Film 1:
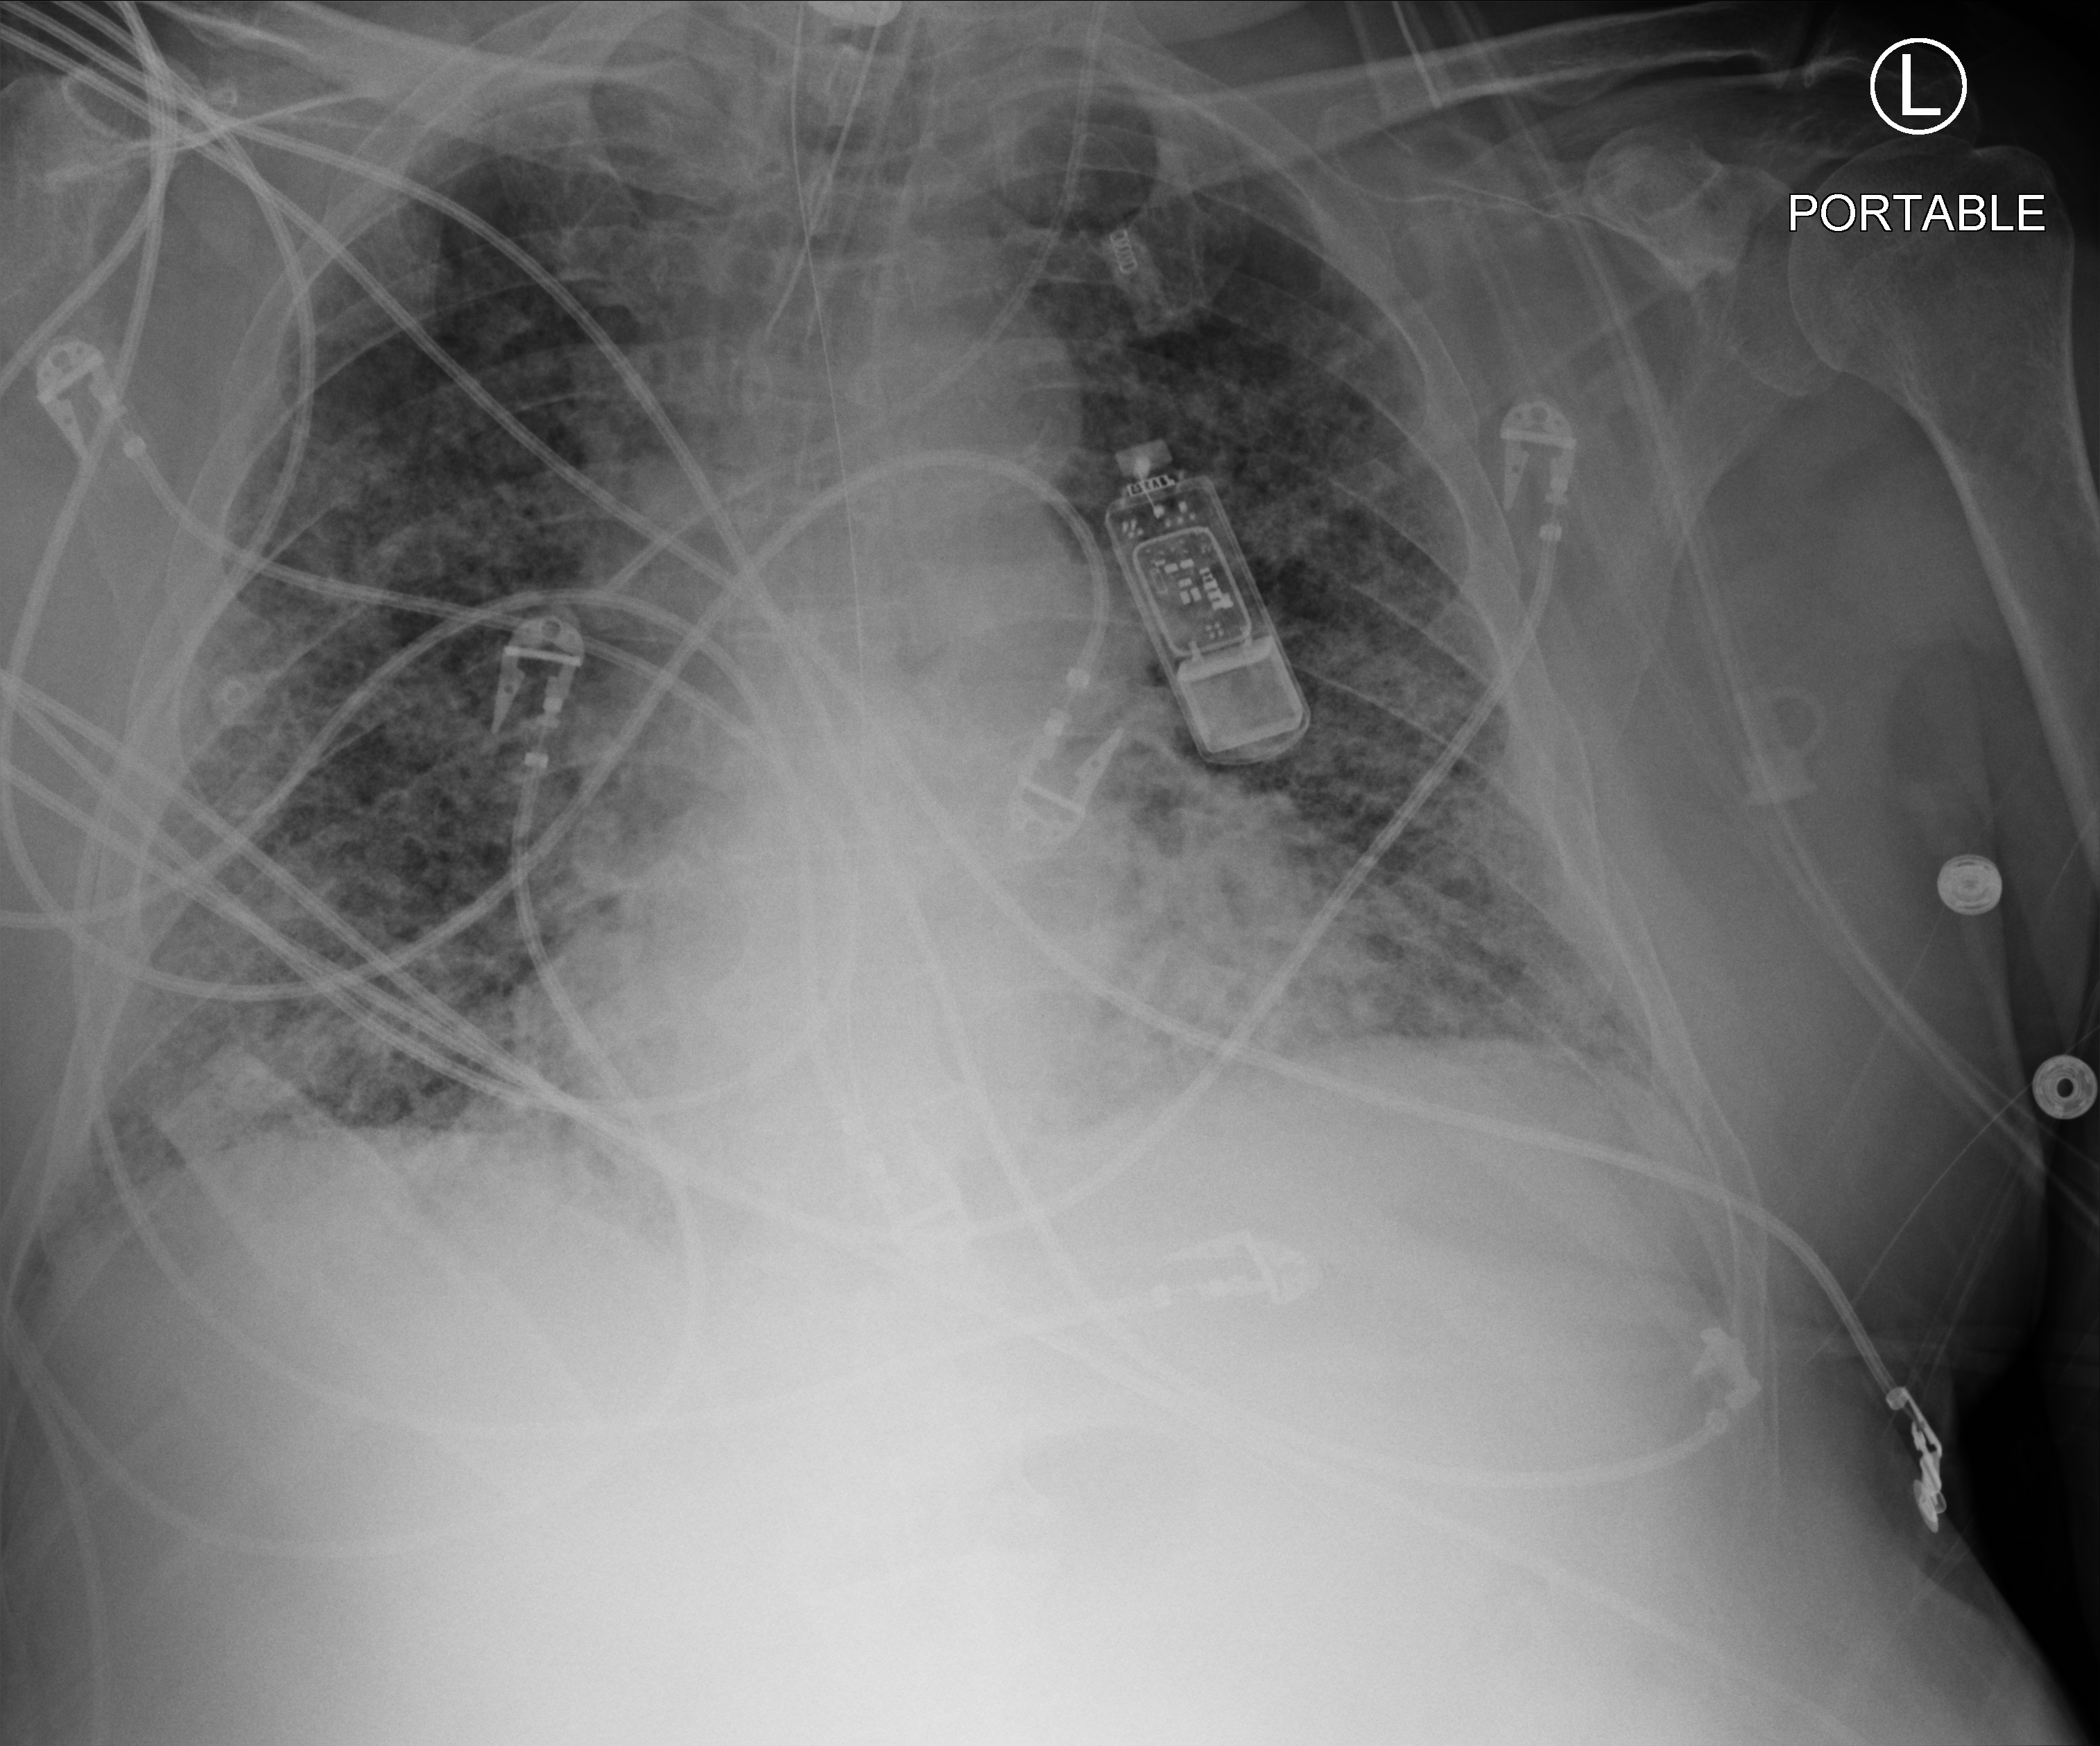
Frontal chest film.
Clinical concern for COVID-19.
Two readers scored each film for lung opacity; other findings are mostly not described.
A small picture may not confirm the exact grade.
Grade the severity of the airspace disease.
Right lung: ground-glass opacity, involving over 75%. Left lung: ground-glass opacity, involving over 75%.
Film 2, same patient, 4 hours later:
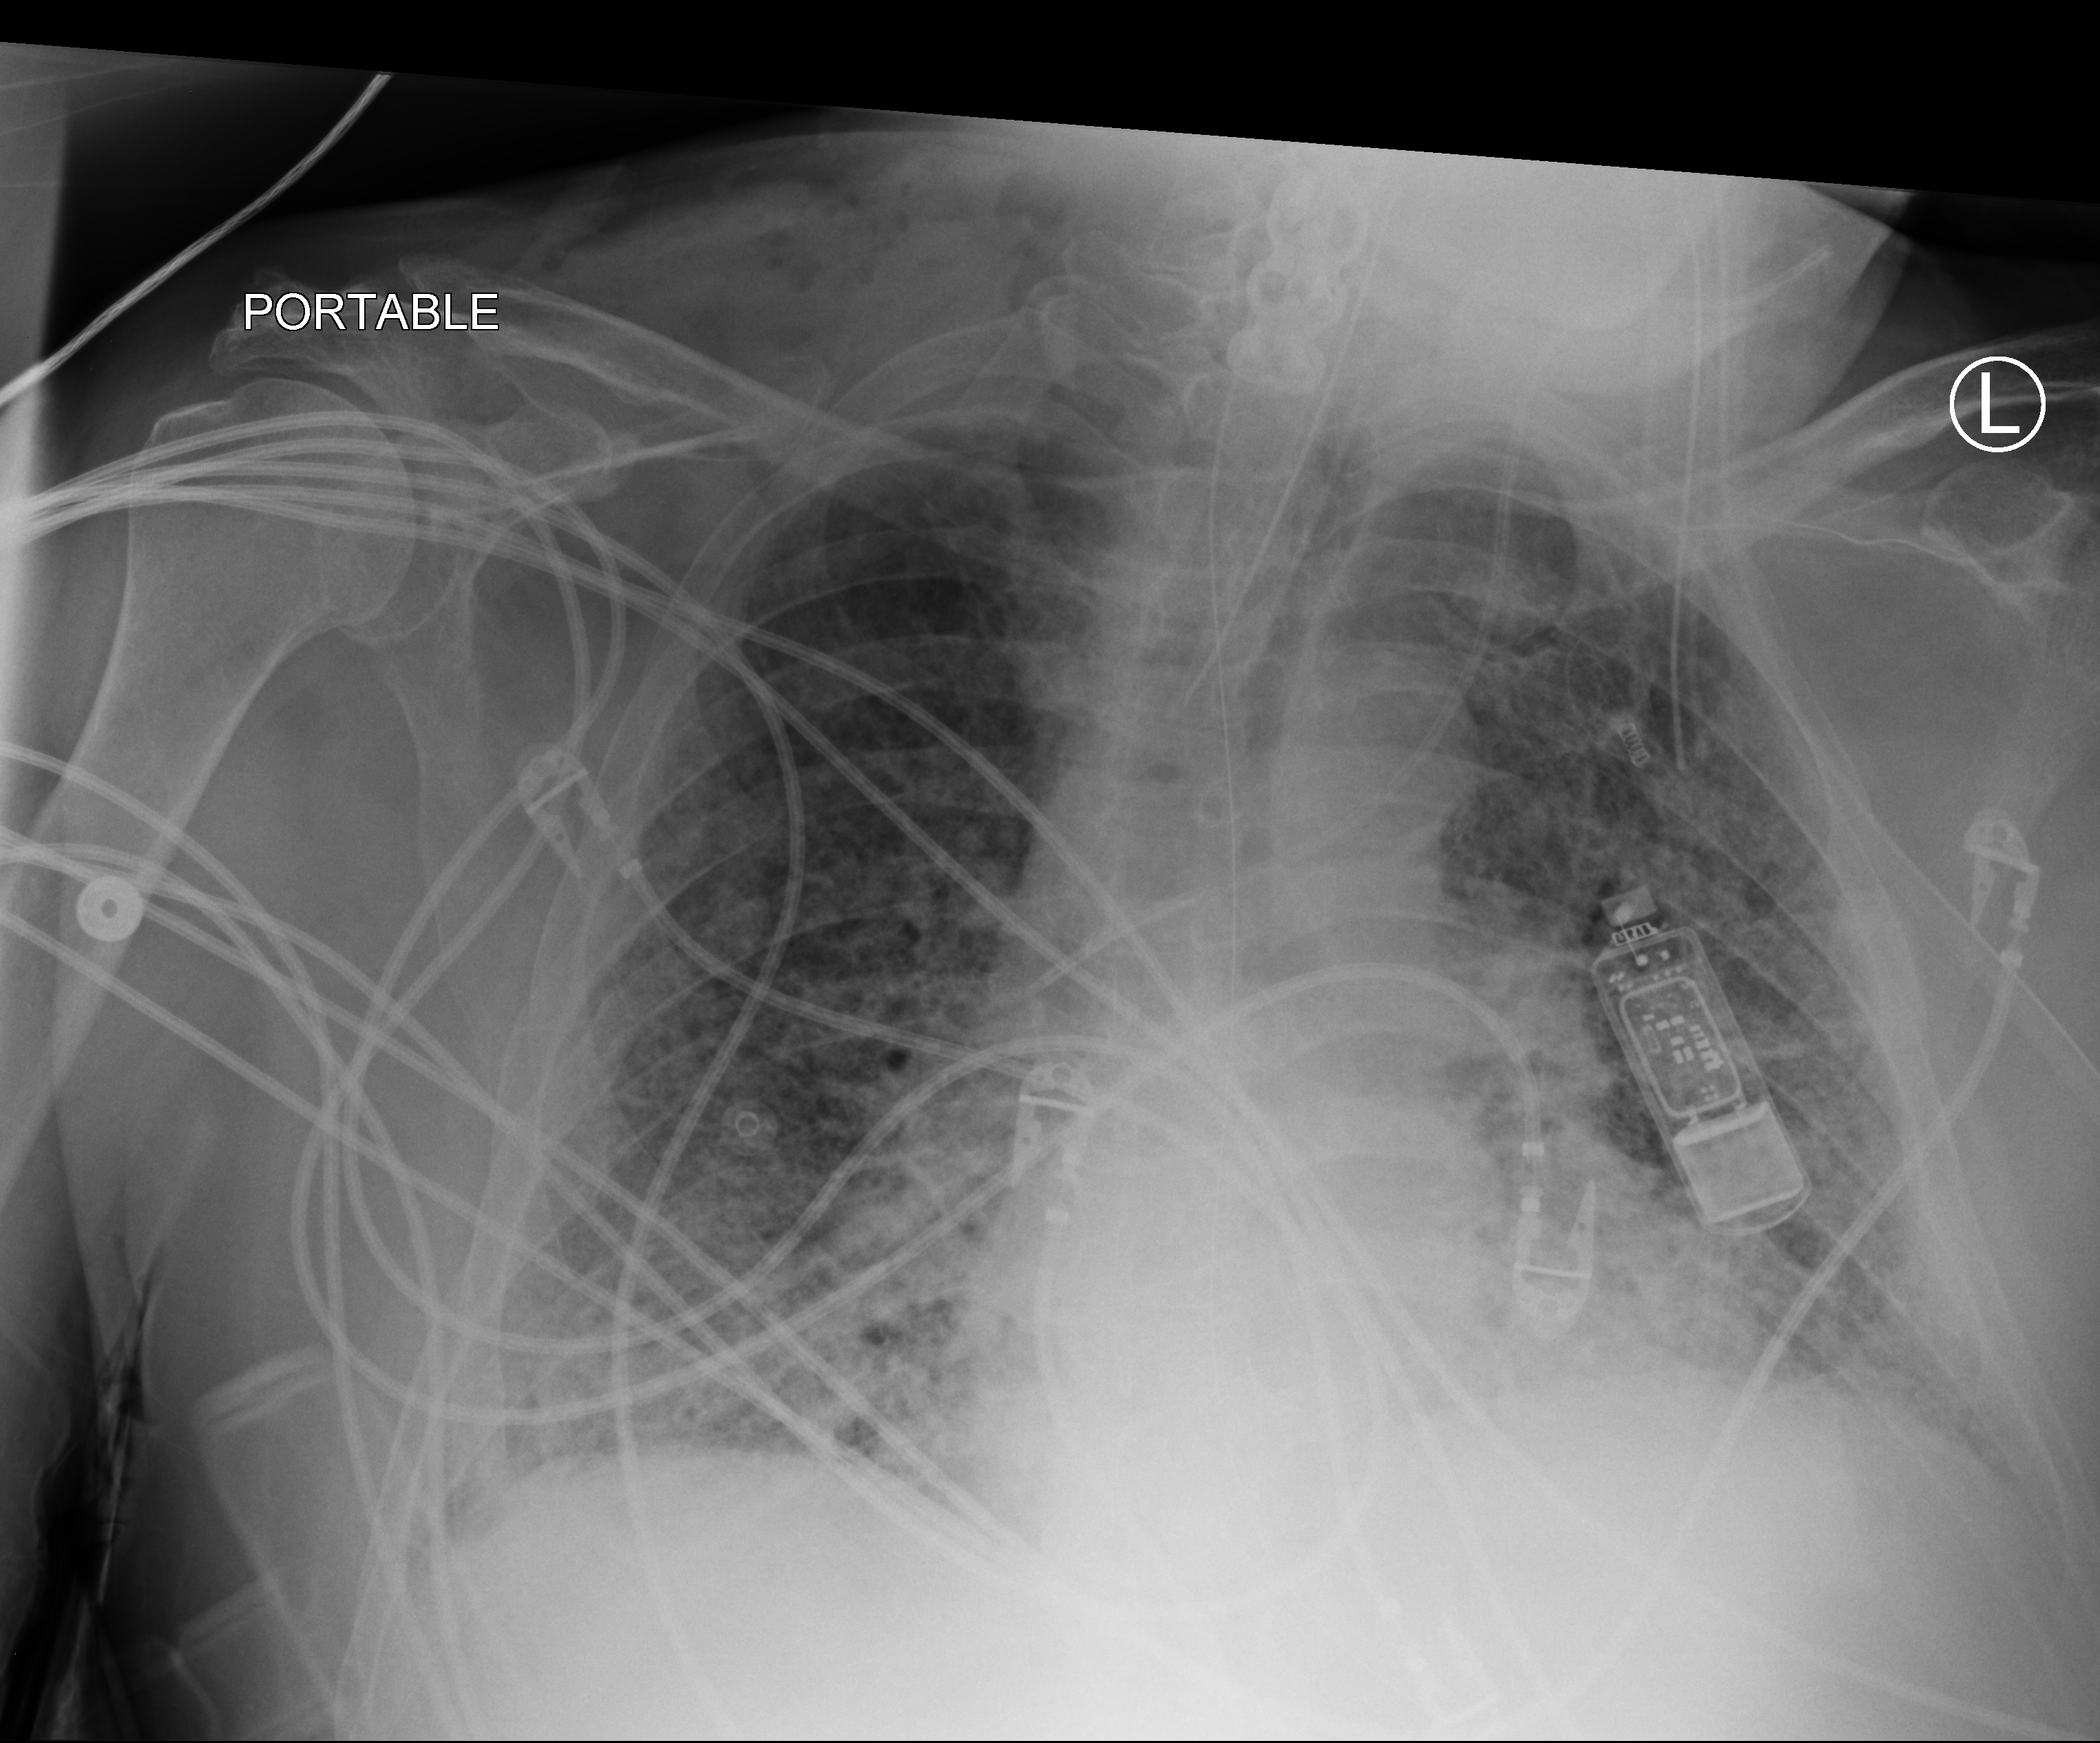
Right lung: ground-glass opacity, involving over 75%. Left lung: ground-glass opacity, involving over 75%.
The first and last films have the same mean total extent, 8 of 8.